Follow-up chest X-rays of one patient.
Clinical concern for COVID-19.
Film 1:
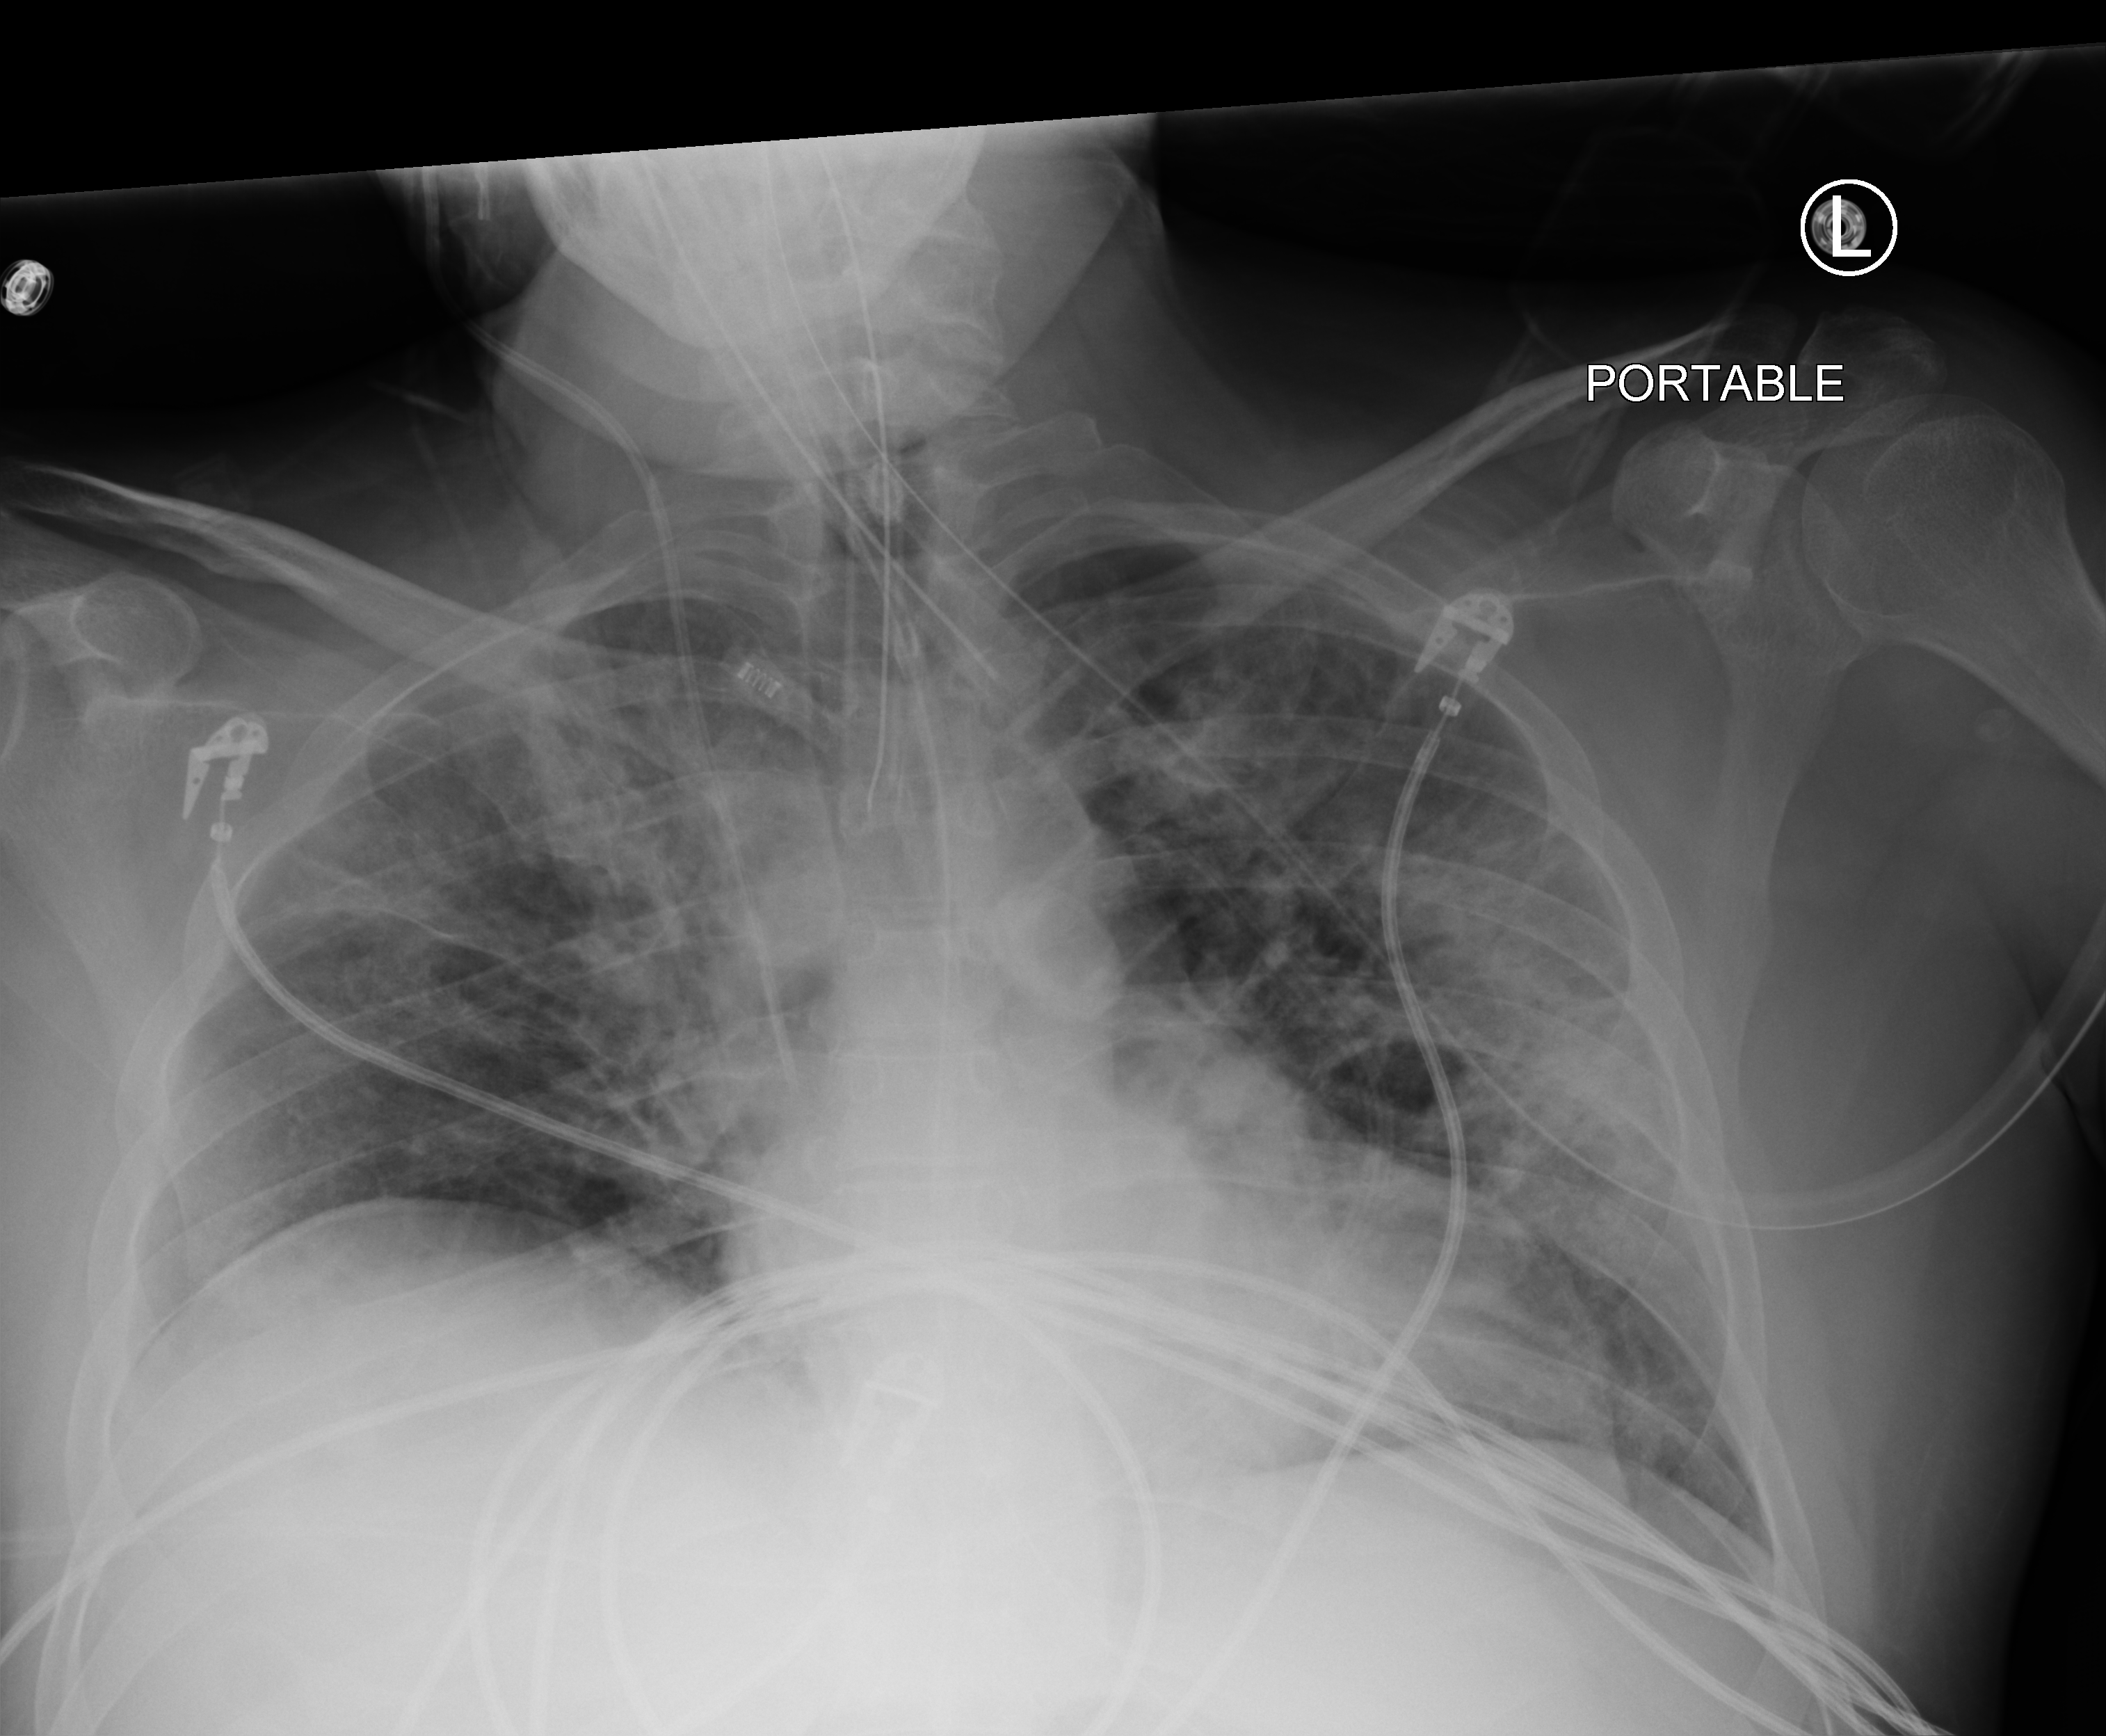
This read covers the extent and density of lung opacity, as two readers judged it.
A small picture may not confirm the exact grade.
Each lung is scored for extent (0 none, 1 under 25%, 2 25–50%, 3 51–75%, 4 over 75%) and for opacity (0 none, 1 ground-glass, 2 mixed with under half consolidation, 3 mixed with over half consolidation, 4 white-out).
Reader 1: extent right 4, left 4 (total 8); opacity right 2, left 2 (total 4).
Reader 2: extent right 4, left 4 (total 8); opacity right 2, left 2 (total 4).
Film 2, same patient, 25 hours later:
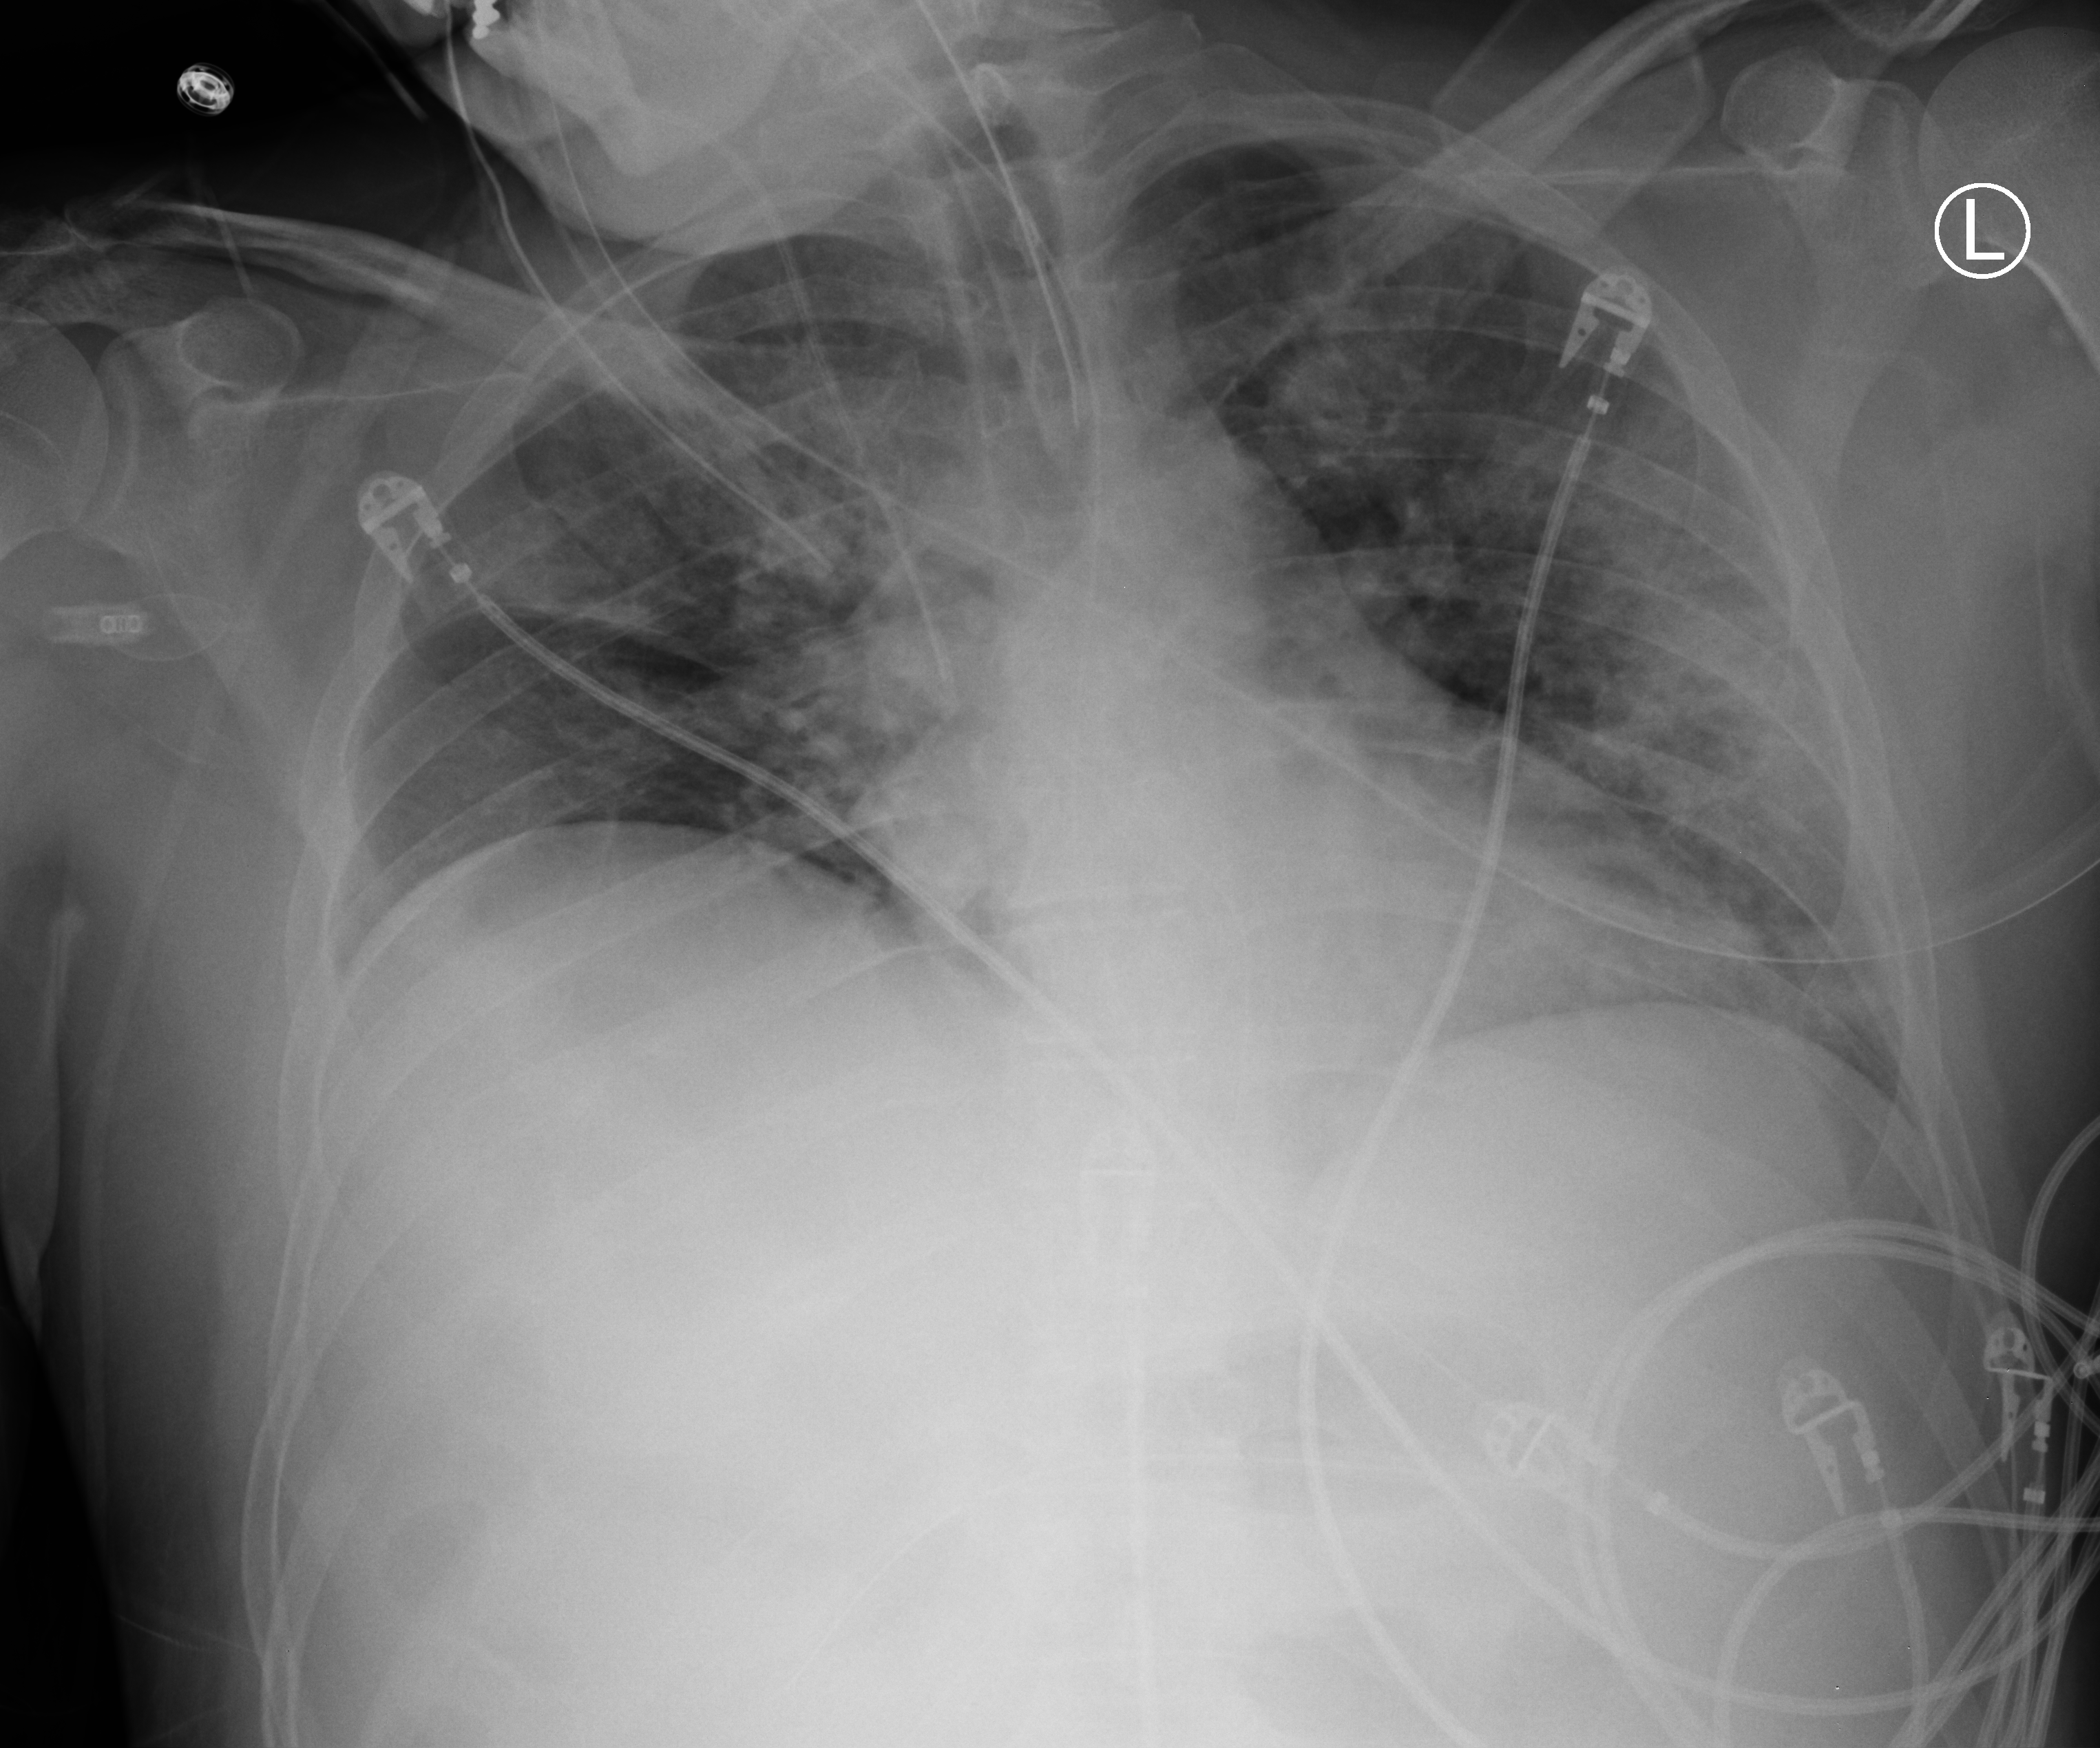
Reader 1: extent right 4, left 4 (total 8); opacity right 2, left 2 (total 4).
Reader 2: extent right 4, left 4 (total 8); opacity right 2, left 2 (total 4).
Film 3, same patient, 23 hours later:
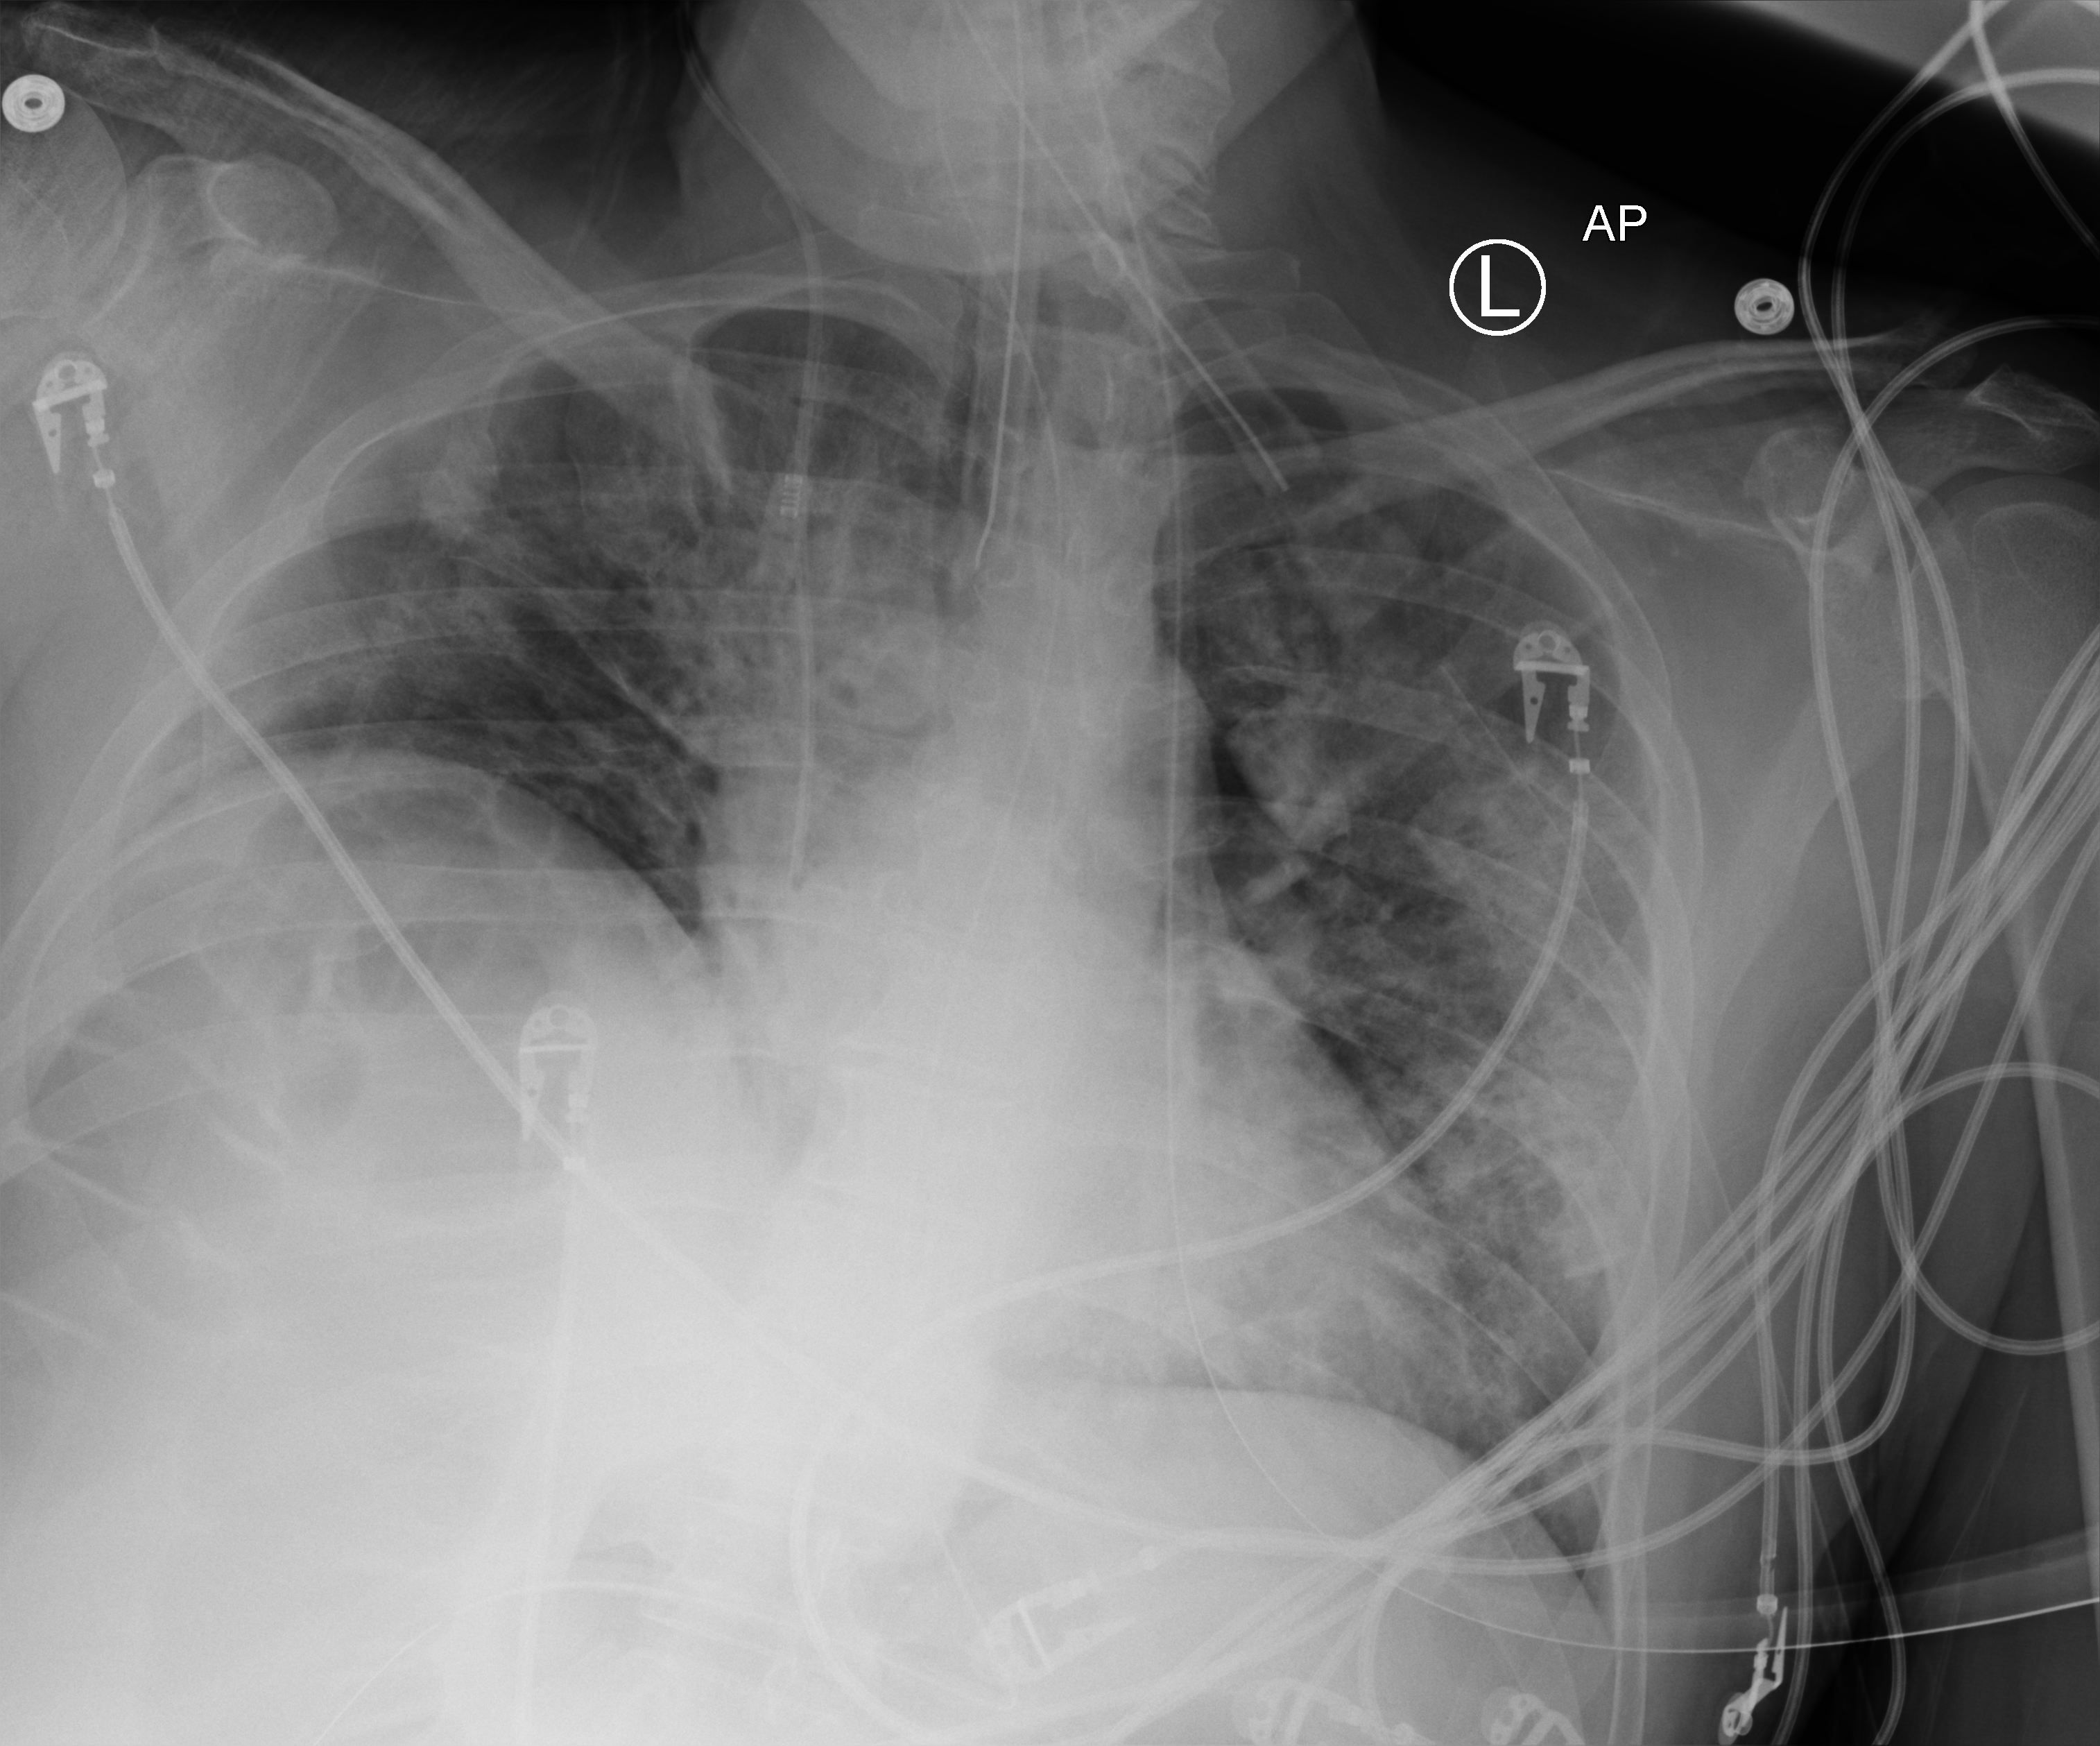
Reader 1: extent right 4, left 4 (total 8); opacity right 2, left 2 (total 4).
Reader 2: extent right 4, left 4 (total 8); opacity right 2, left 2 (total 4).
Mean total extent is 8 of 8 on both the first and the last film.